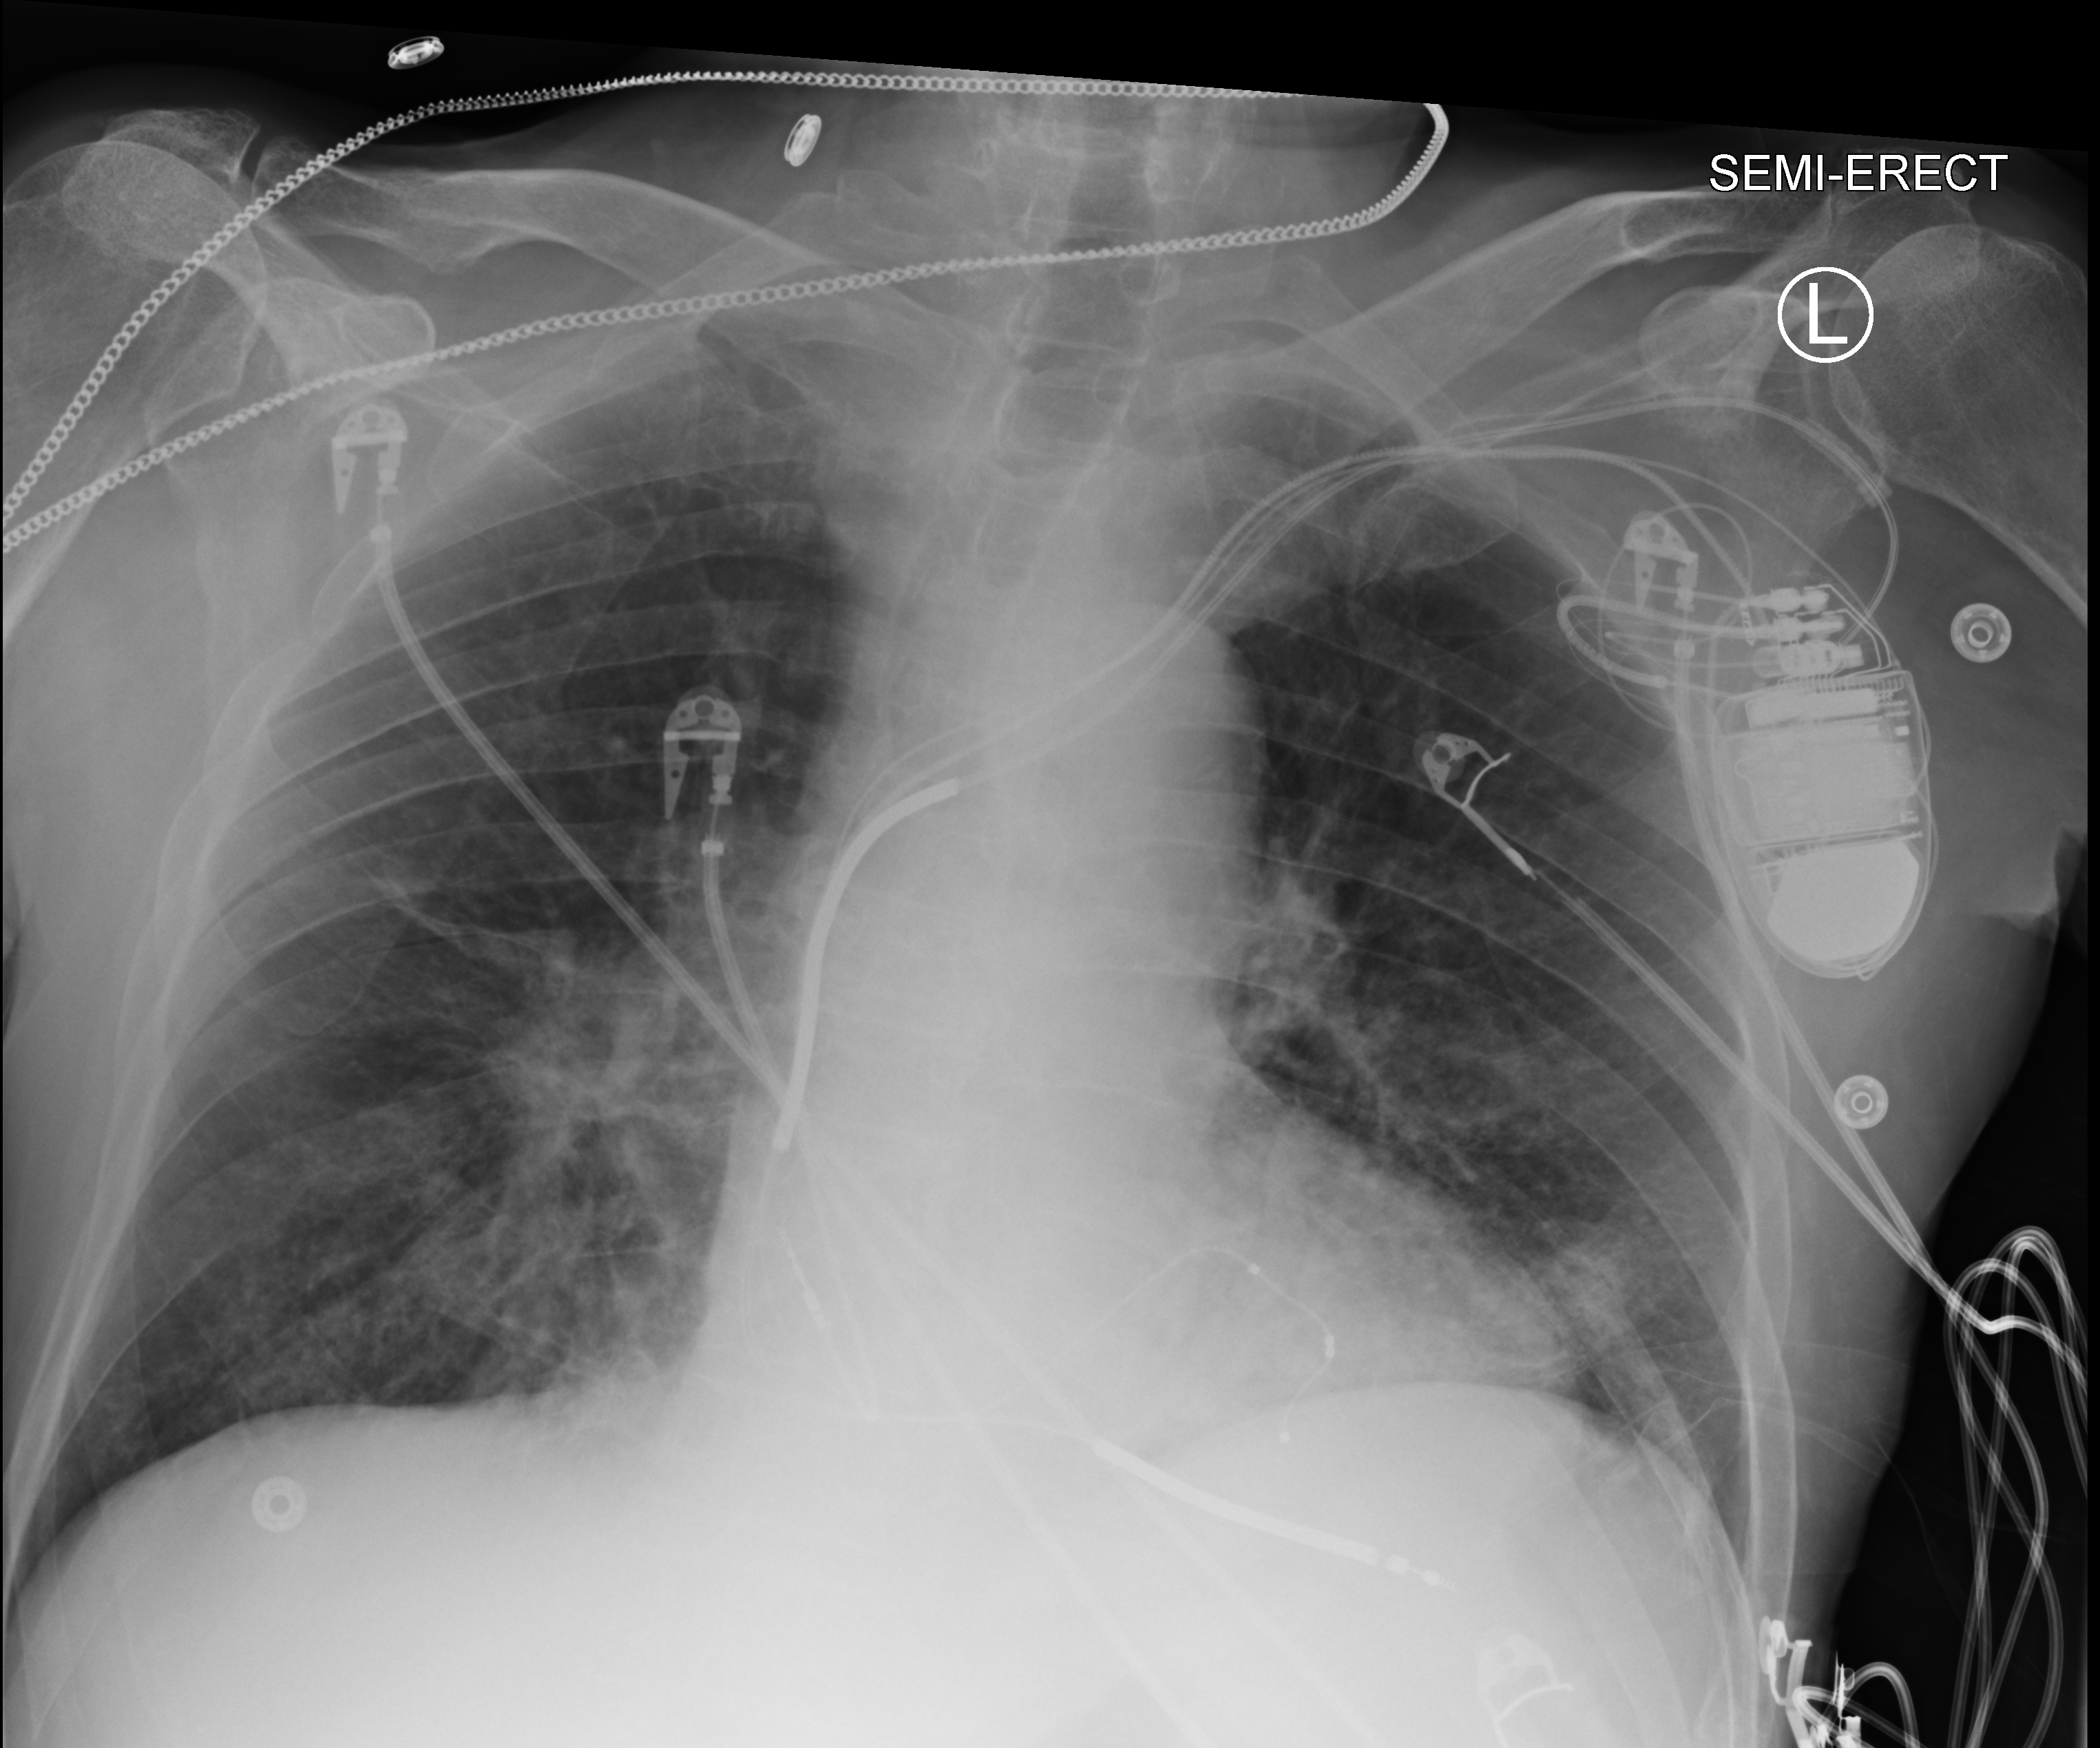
Chest X-ray, frontal view.
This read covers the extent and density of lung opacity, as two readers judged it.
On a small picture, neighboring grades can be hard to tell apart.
Right lung: one reader saw ground-glass opacity, involving under 25%; the other saw mixed opacity, mostly ground-glass, involving under 25%. Left lung: mixed opacity, mostly ground-glass, involving under 25%.